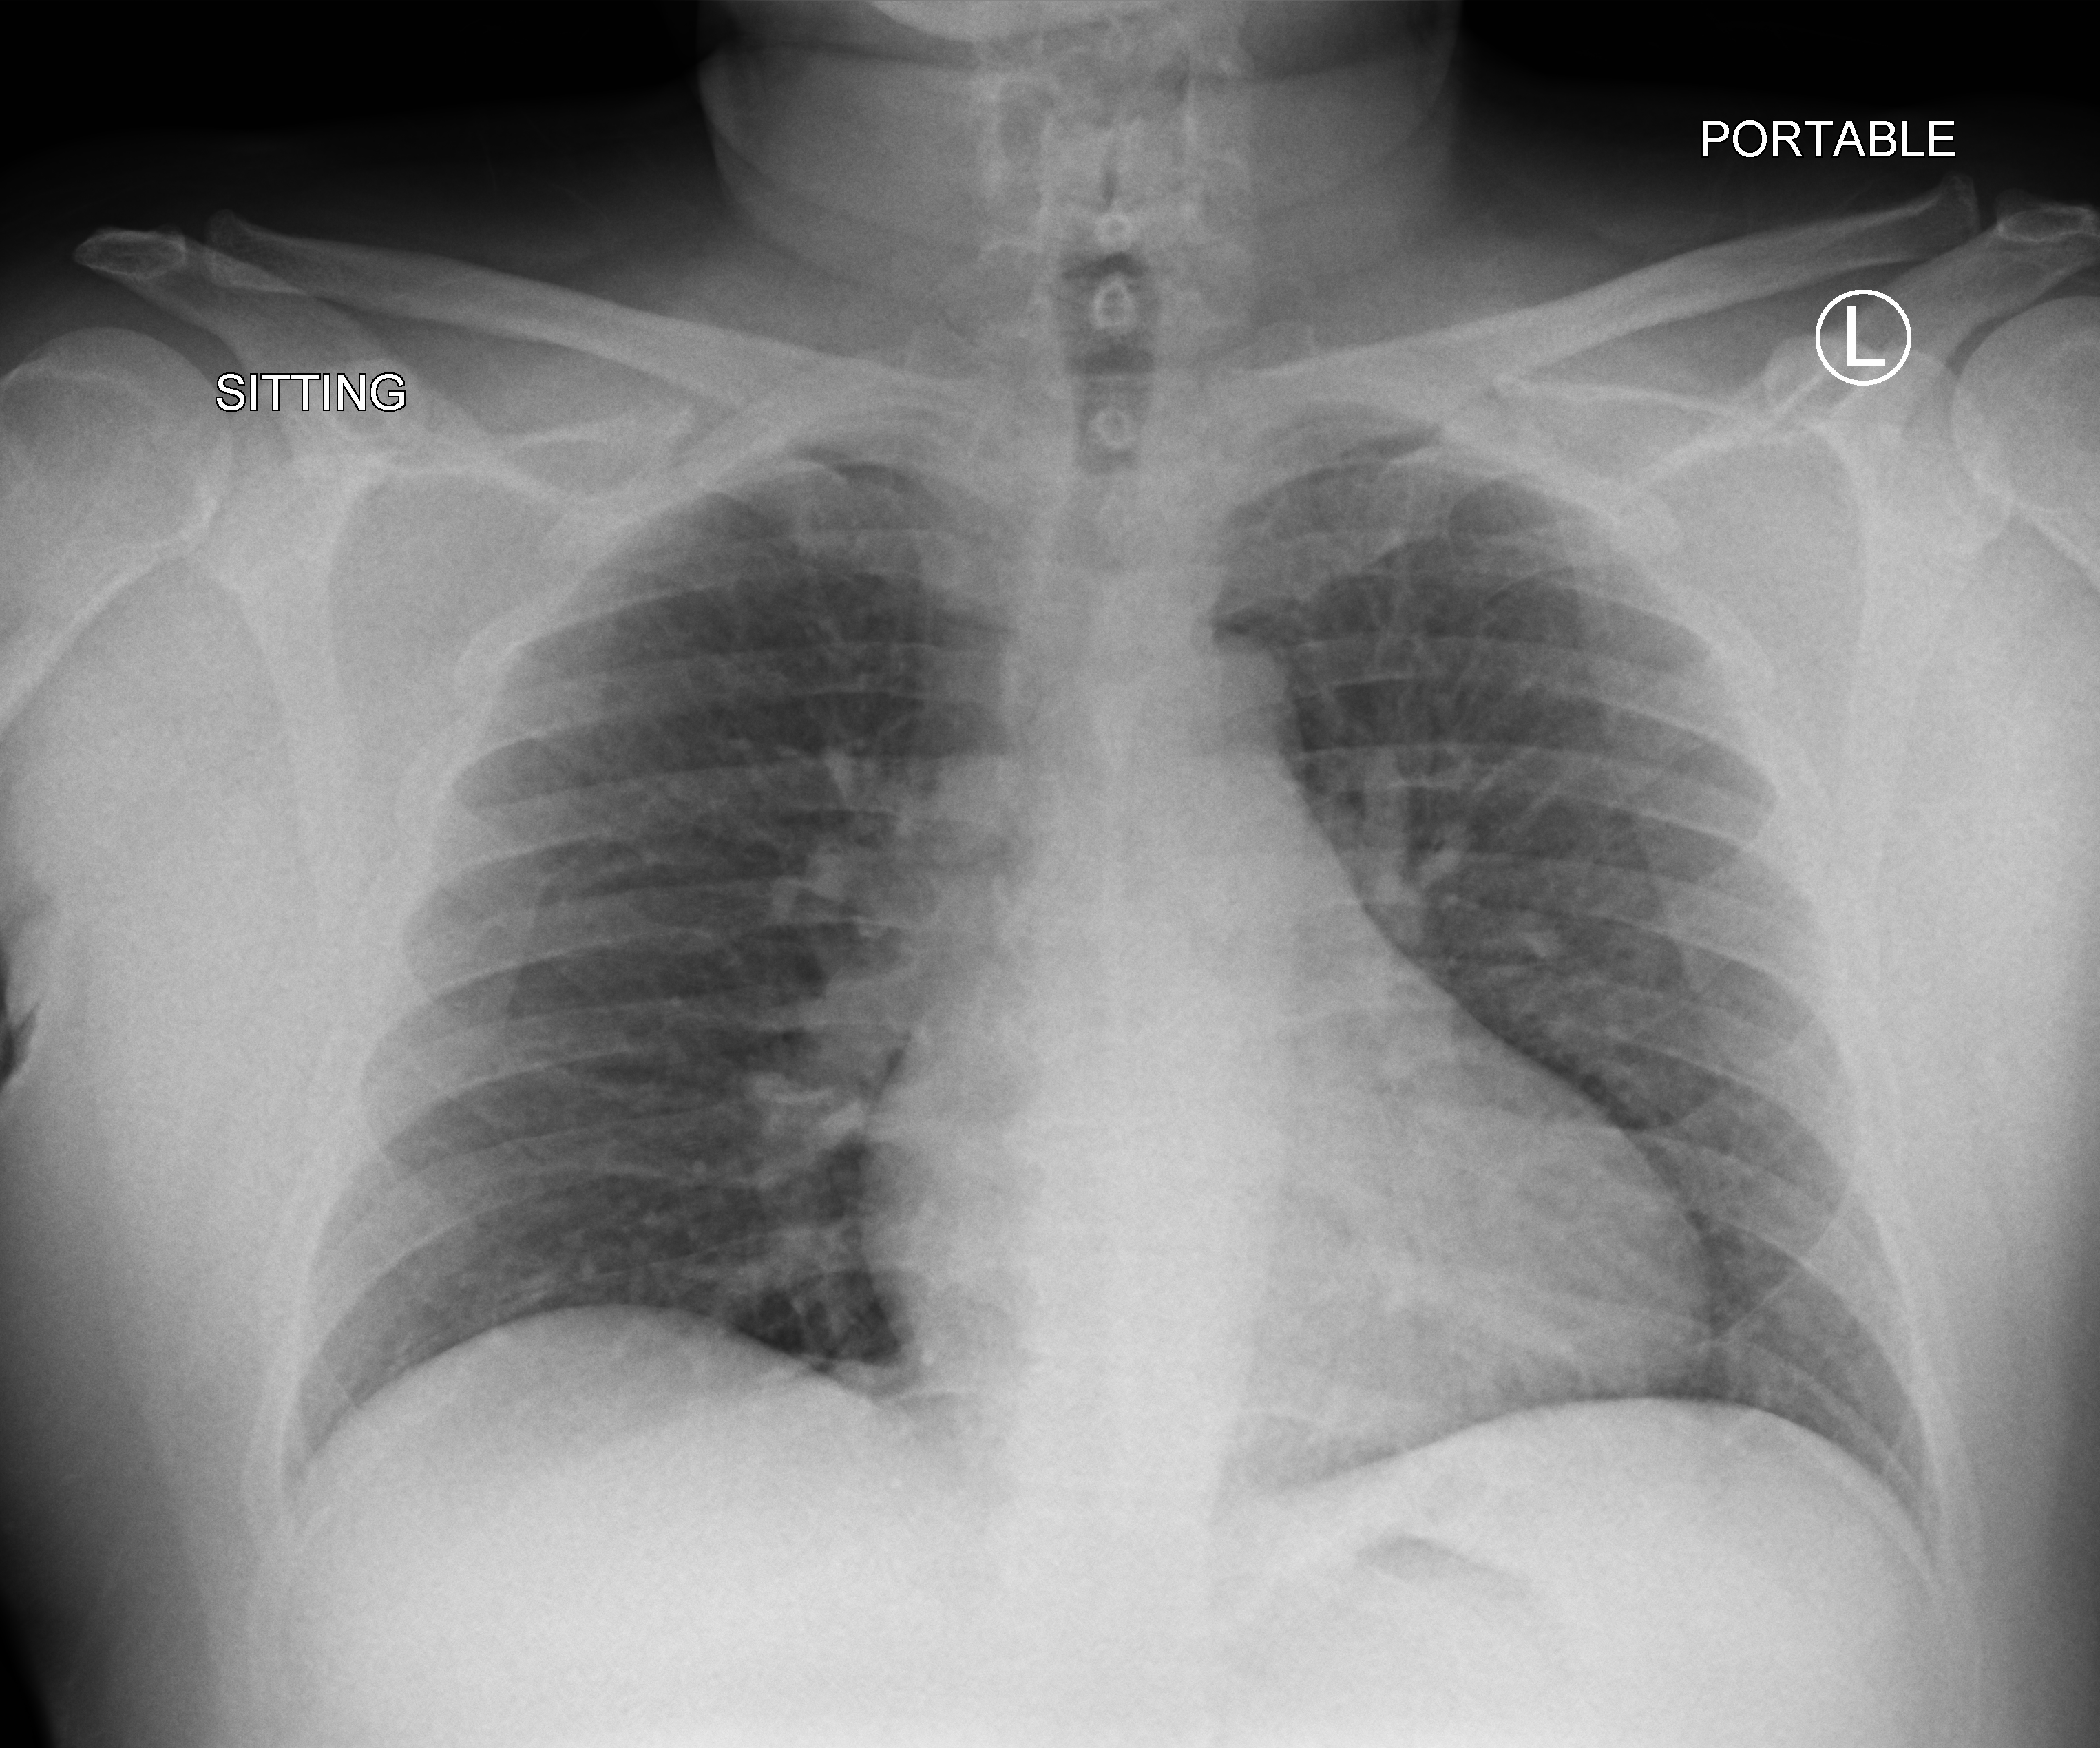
Chest X-ray, frontal view.
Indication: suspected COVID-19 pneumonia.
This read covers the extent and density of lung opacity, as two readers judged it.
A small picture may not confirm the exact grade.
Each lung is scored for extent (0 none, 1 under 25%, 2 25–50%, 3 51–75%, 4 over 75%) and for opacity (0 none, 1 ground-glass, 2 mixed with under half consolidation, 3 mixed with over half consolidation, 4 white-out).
{"reads": [{"right_extent": 0, "right_opacity": 0, "left_extent": 0, "left_opacity": 0}, {"right_extent": 0, "right_opacity": 0, "left_extent": 0, "left_opacity": 0}]}